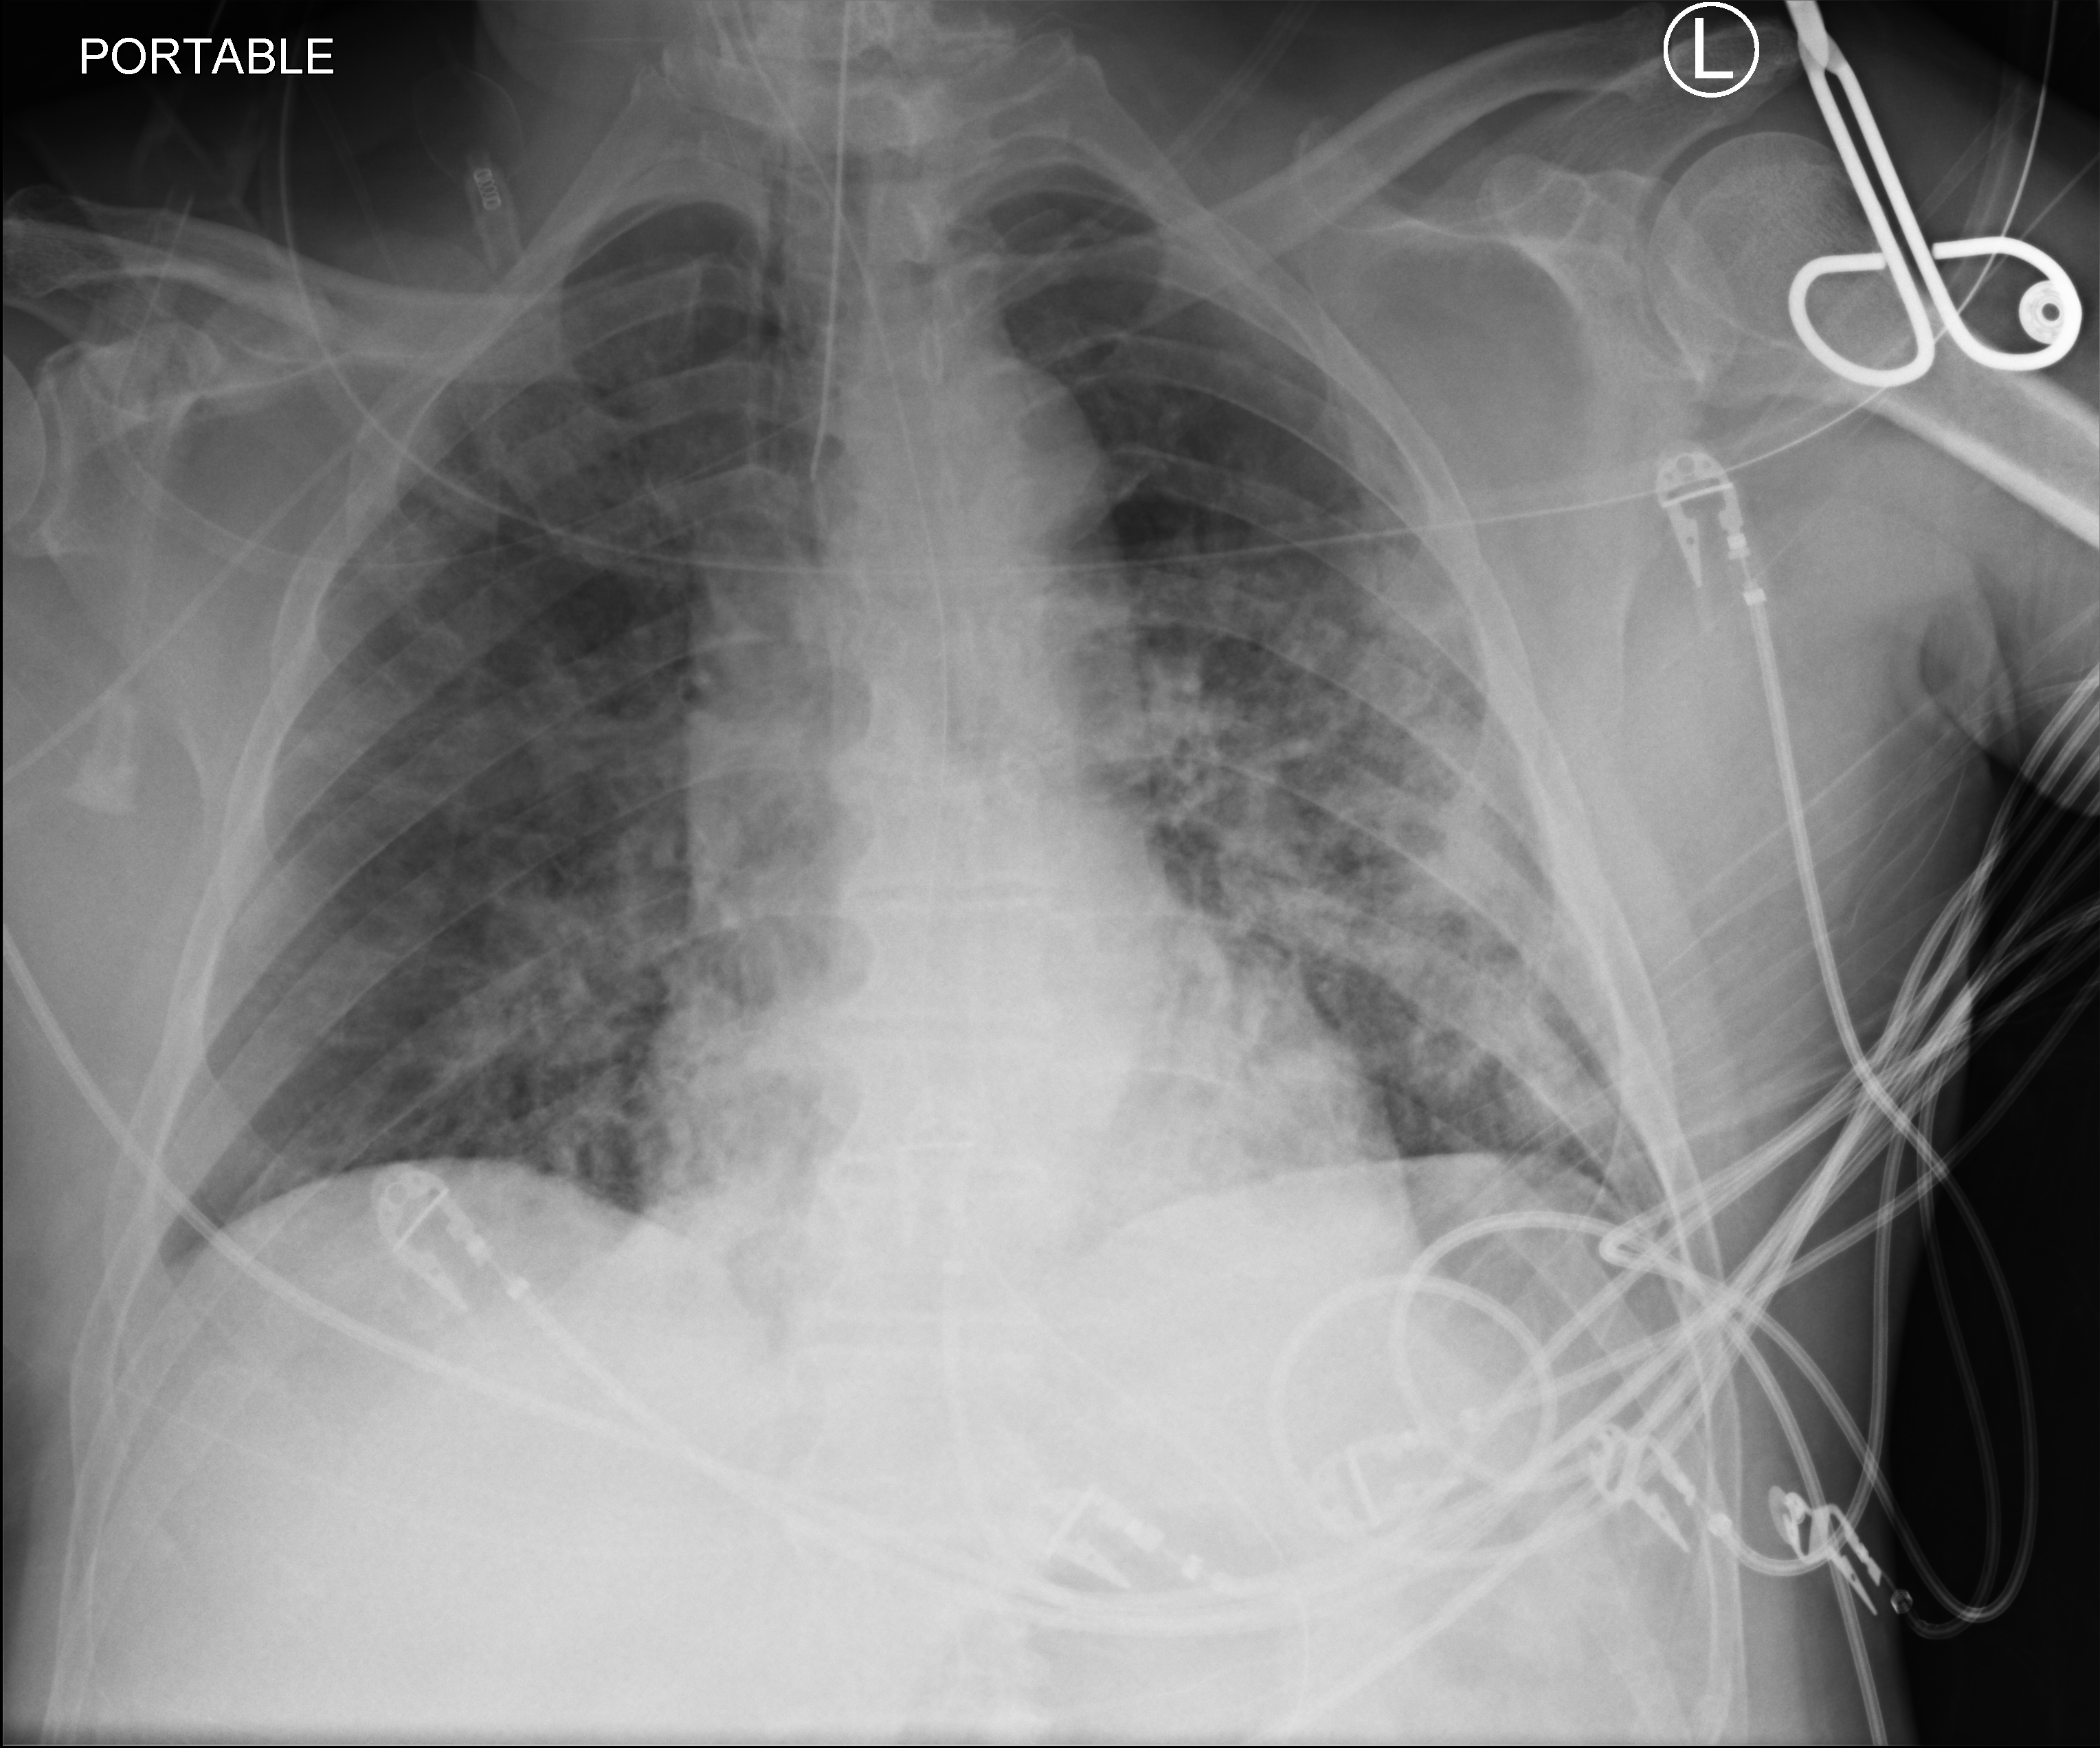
Frontal chest film.
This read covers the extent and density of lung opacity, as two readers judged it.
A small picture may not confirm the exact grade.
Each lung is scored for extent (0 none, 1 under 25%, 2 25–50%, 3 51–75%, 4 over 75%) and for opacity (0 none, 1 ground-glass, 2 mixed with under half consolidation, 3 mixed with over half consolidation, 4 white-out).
Reader 1: extent right 3, left 4 (total 7); opacity right 2, left 3 (total 5).
Reader 2: extent right 3, left 3 (total 6); opacity right 3, left 3 (total 6).